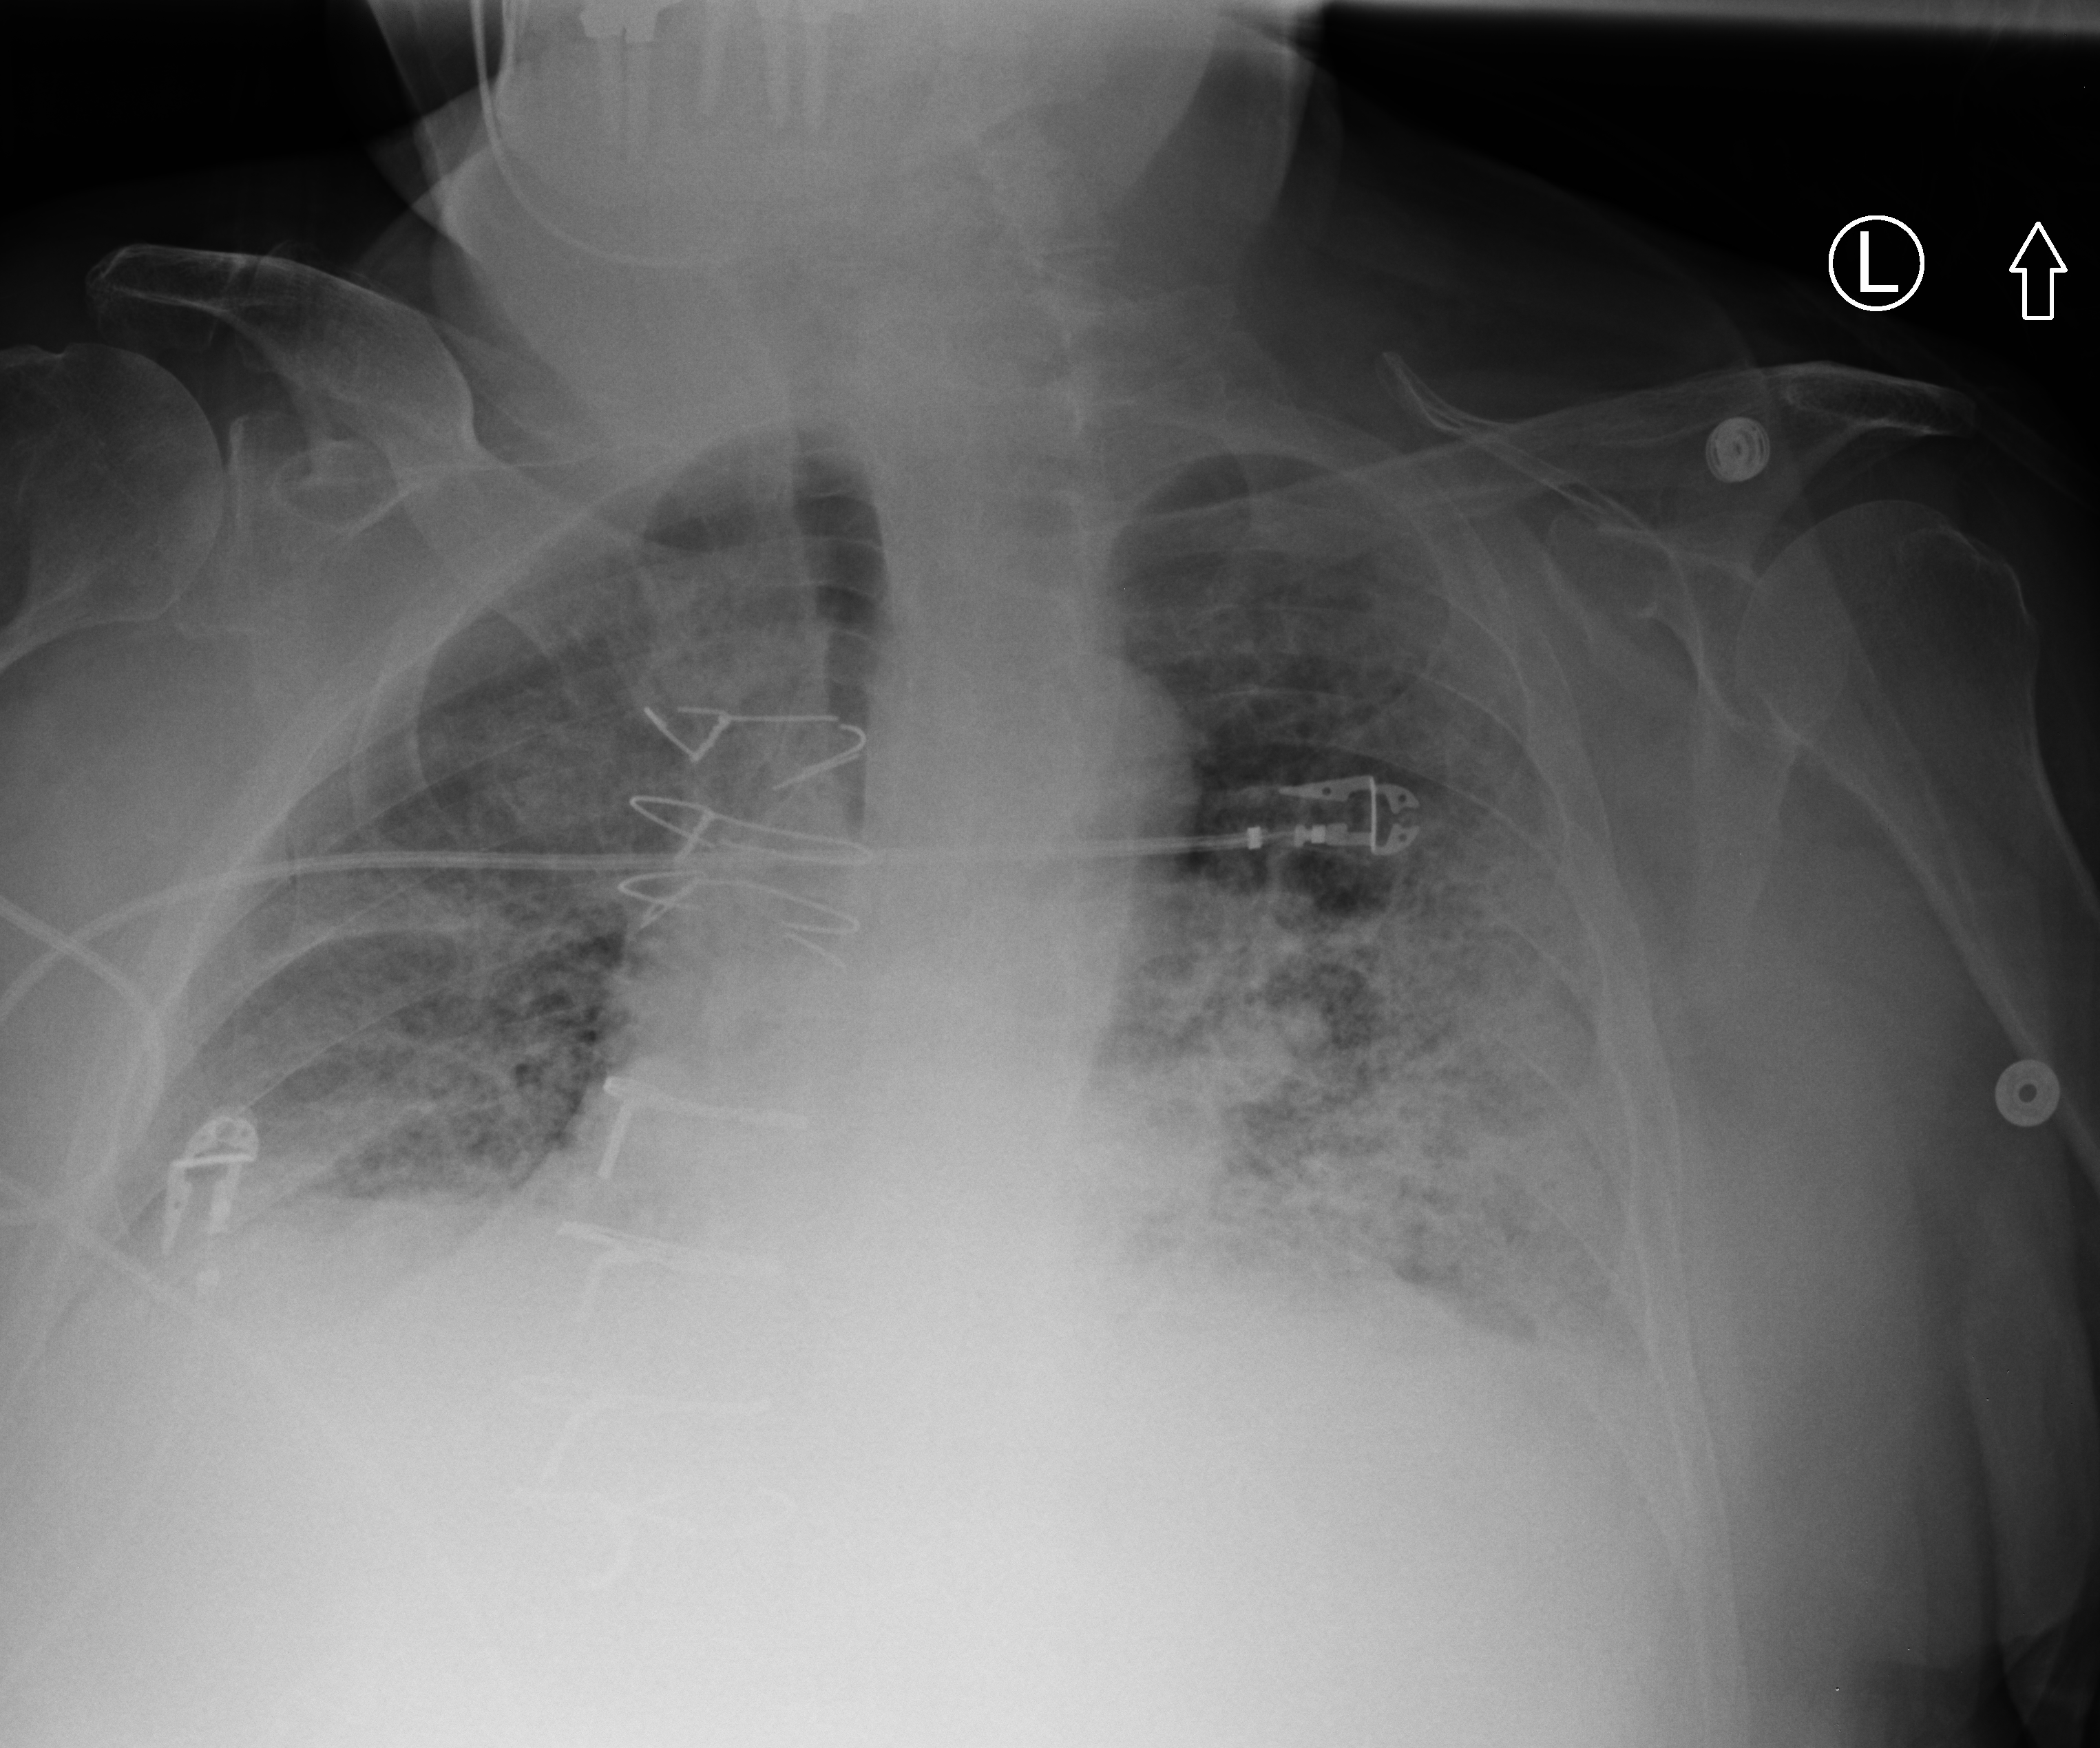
Frontal chest film.
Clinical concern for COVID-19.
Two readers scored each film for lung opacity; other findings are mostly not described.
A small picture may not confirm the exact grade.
Right lung: mixed opacity, mostly ground-glass, involving 51–75%. Left lung: mixed opacity, mostly consolidation, involving 51–75%.